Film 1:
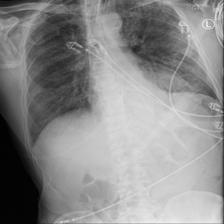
Frontal chest radiograph.
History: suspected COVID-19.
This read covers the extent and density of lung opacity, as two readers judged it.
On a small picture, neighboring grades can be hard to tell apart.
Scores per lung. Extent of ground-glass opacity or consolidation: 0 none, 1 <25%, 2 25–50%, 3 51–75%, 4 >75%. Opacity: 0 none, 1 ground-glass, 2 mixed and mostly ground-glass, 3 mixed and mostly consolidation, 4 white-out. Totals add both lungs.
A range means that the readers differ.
Right lung extent 1–2, opacity 1; left lung extent 4, opacity 3. Mean totals: extent 5.5 of 8, opacity 4 of 8.
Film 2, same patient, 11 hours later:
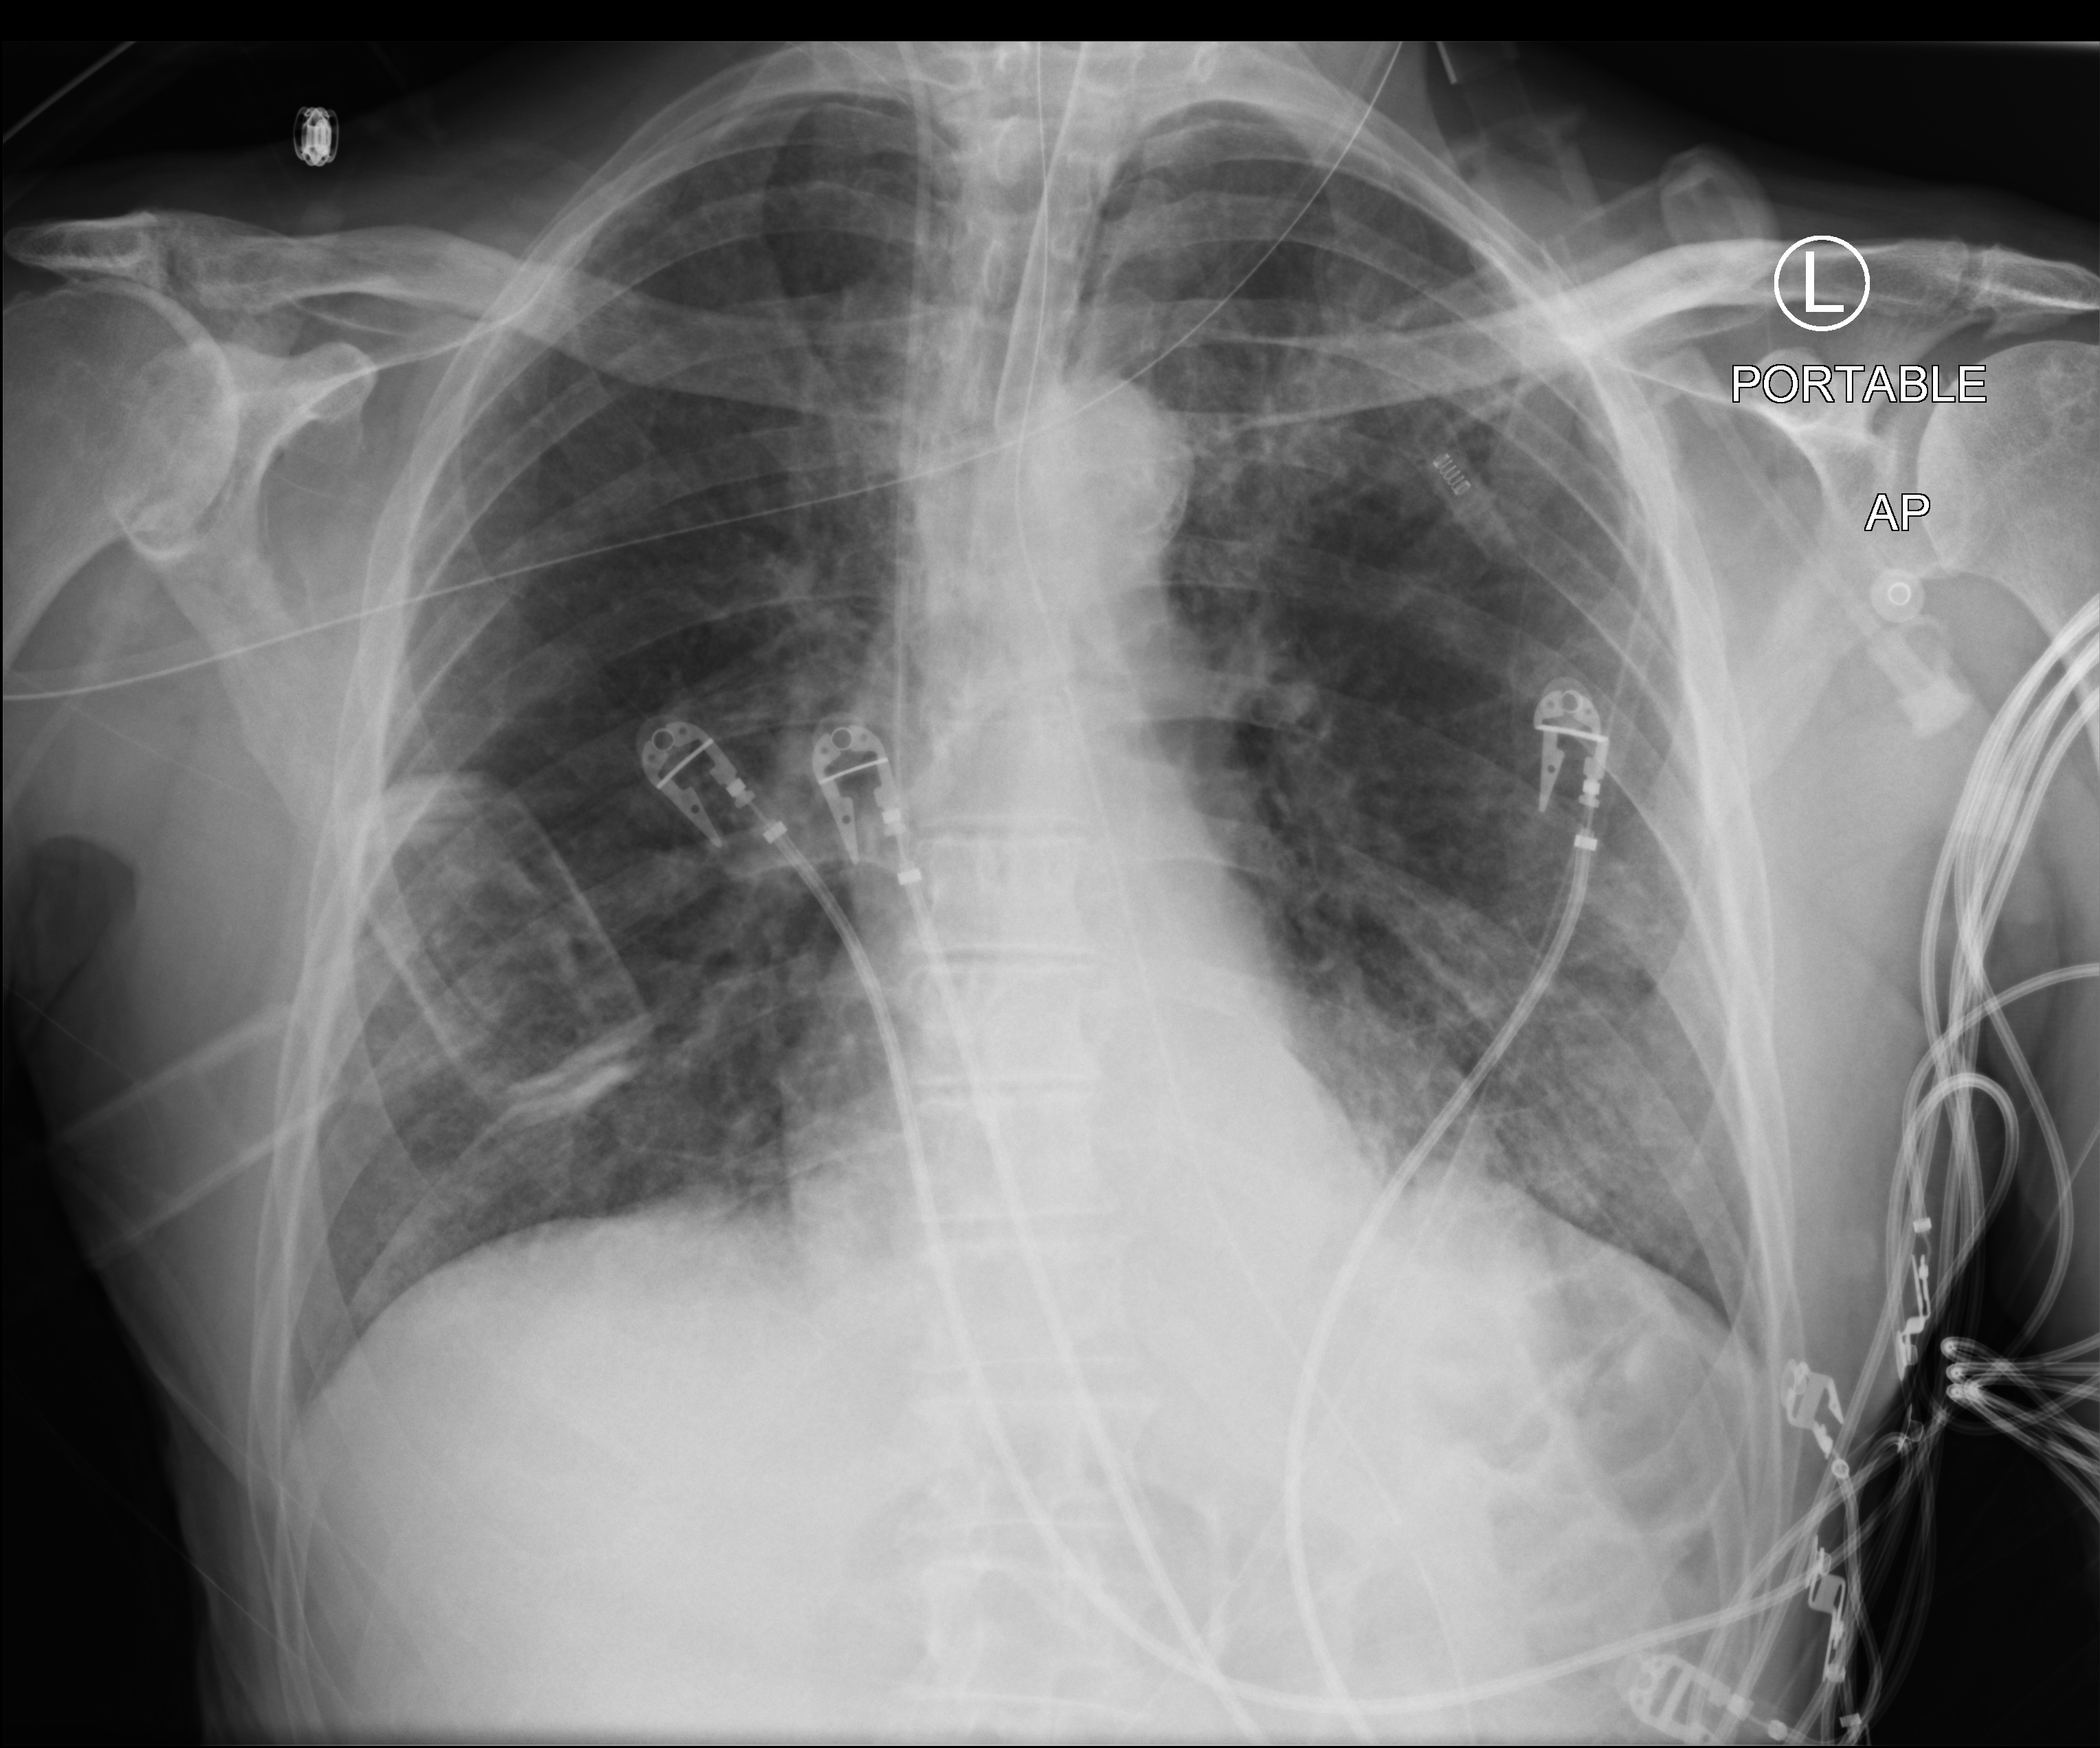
Right lung extent 2, opacity 1; left lung extent 3, opacity 2. Mean totals: extent 5 of 8, opacity 3 of 8.
Mean total extent fell from 5.5 of 8 on the first film to 5 on the last.